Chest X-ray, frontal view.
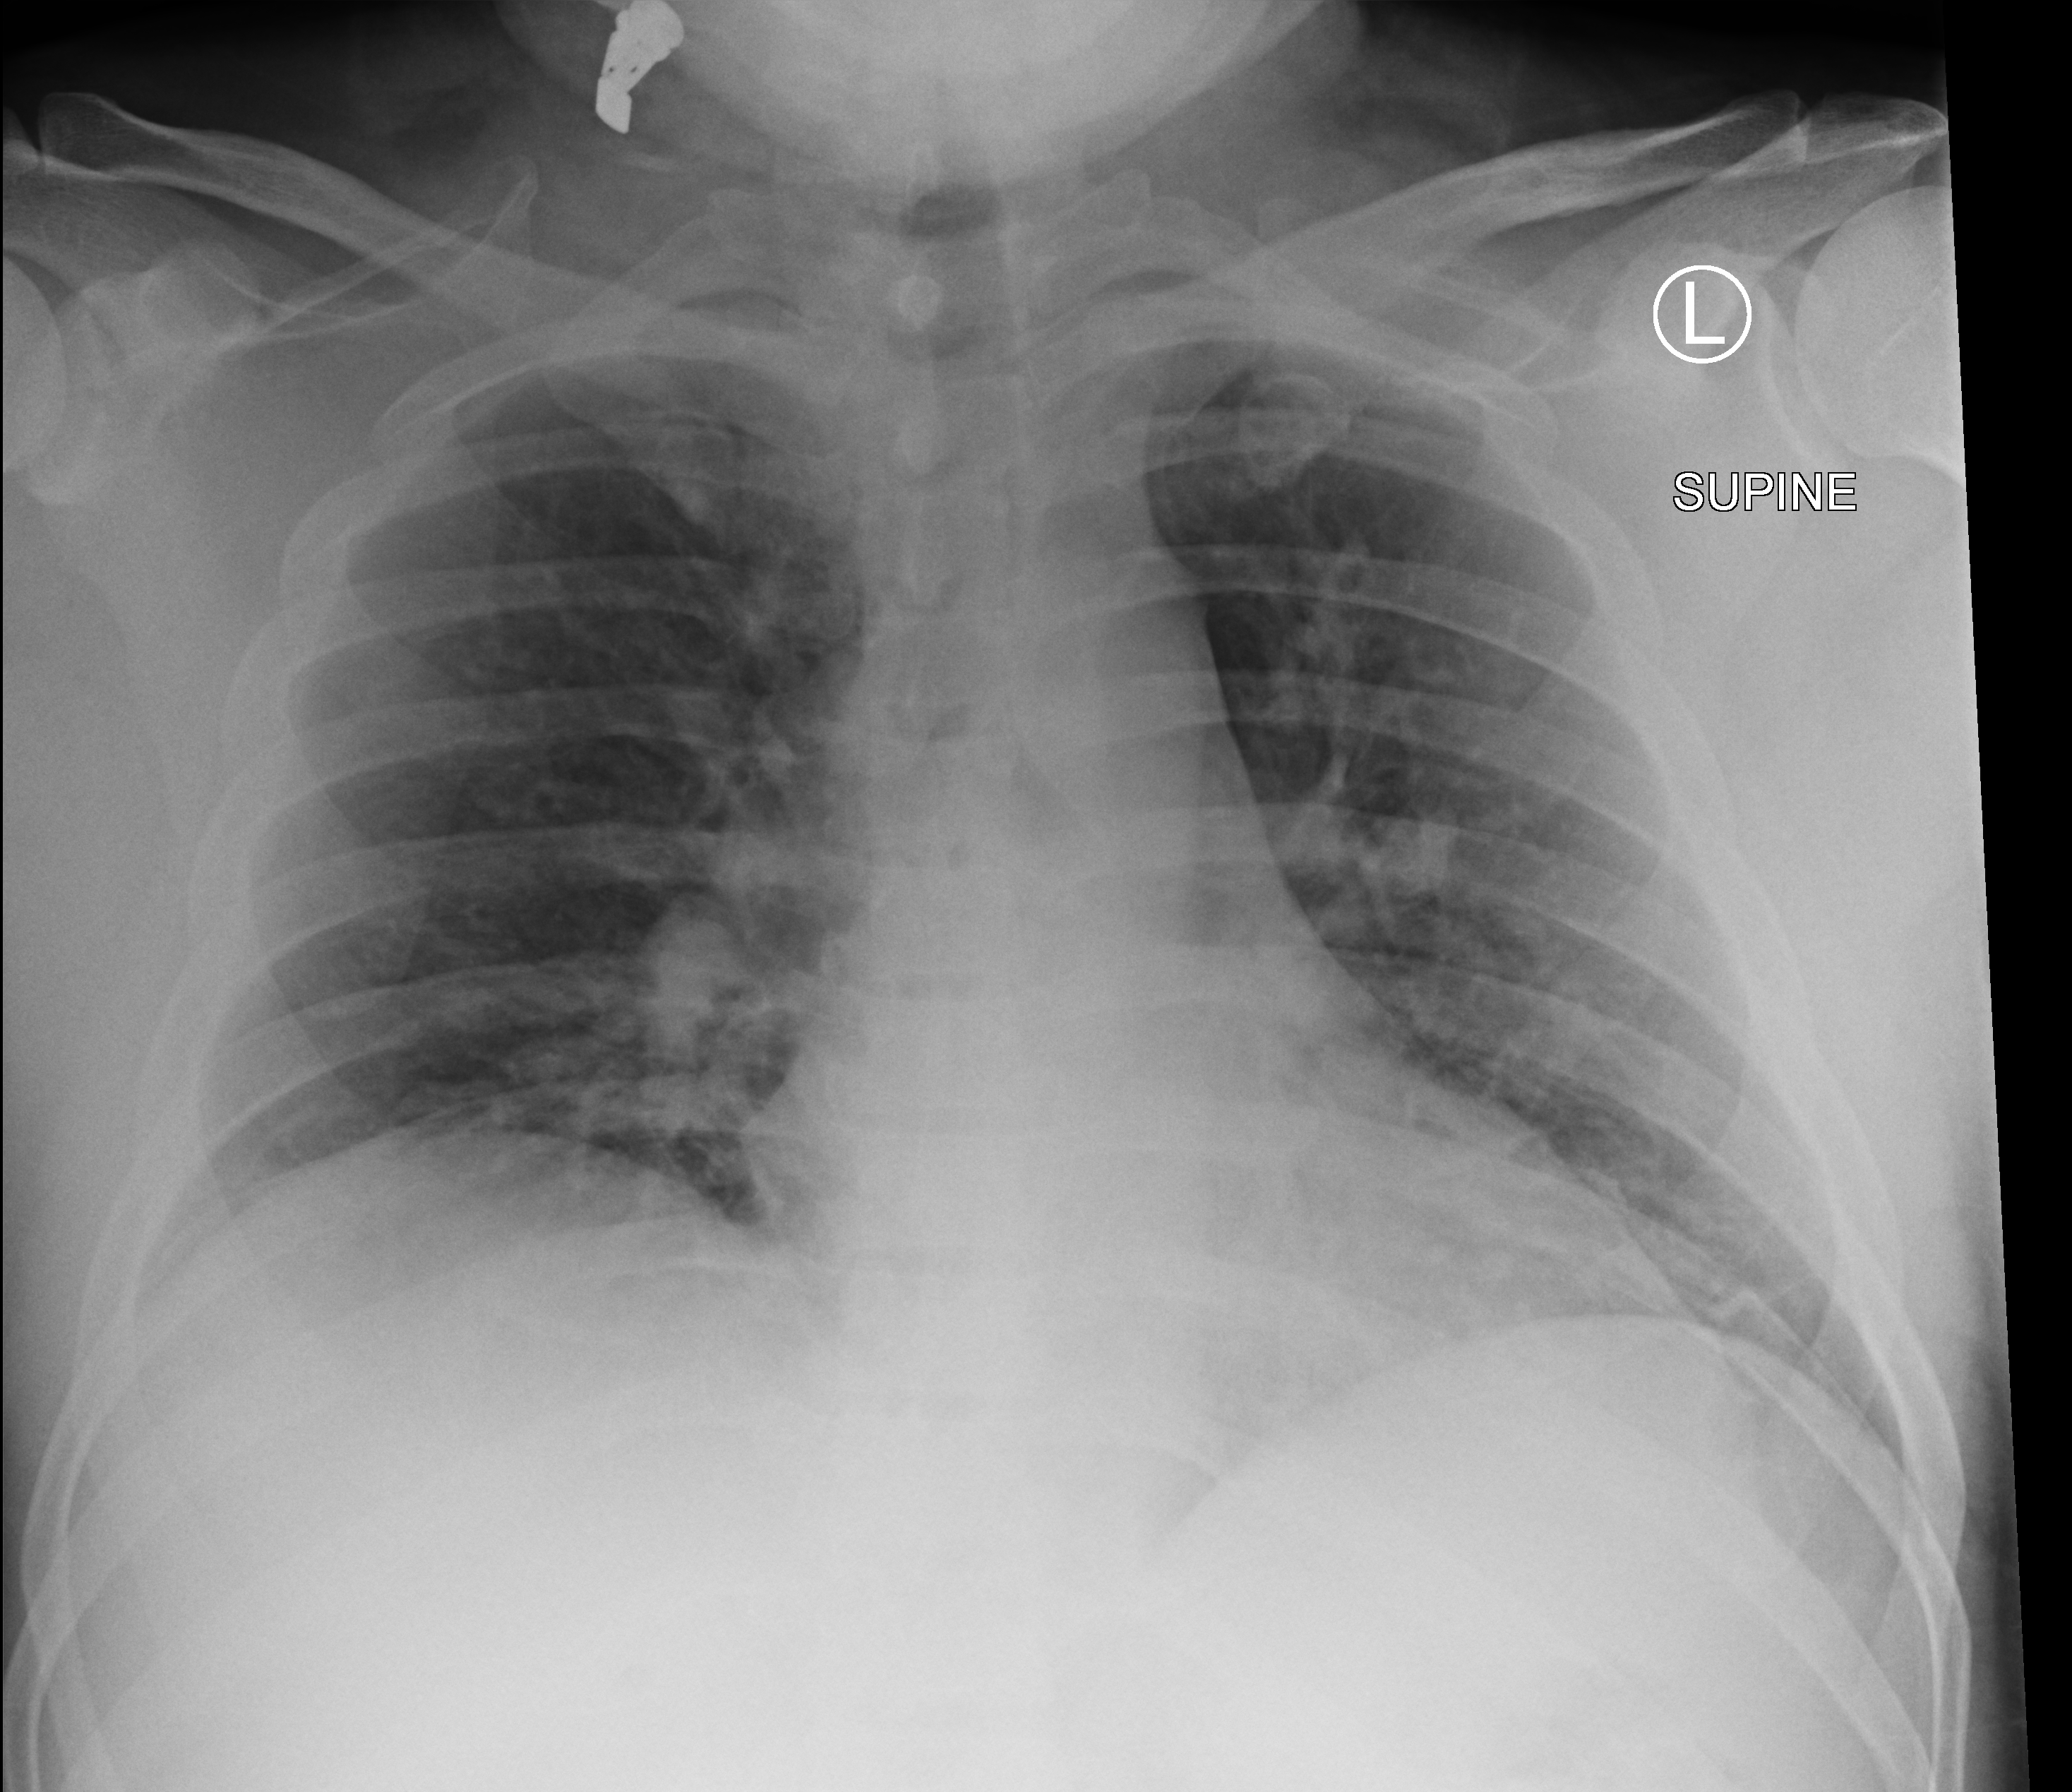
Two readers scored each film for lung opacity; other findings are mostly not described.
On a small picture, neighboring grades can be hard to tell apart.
Right lung: one reader saw mixed opacity, mostly ground-glass, involving under 25%; the other saw ground-glass opacity, involving under 25%. Left lung: one reader saw mixed opacity, mostly ground-glass, involving under 25%; the other saw ground-glass opacity, involving under 25%.